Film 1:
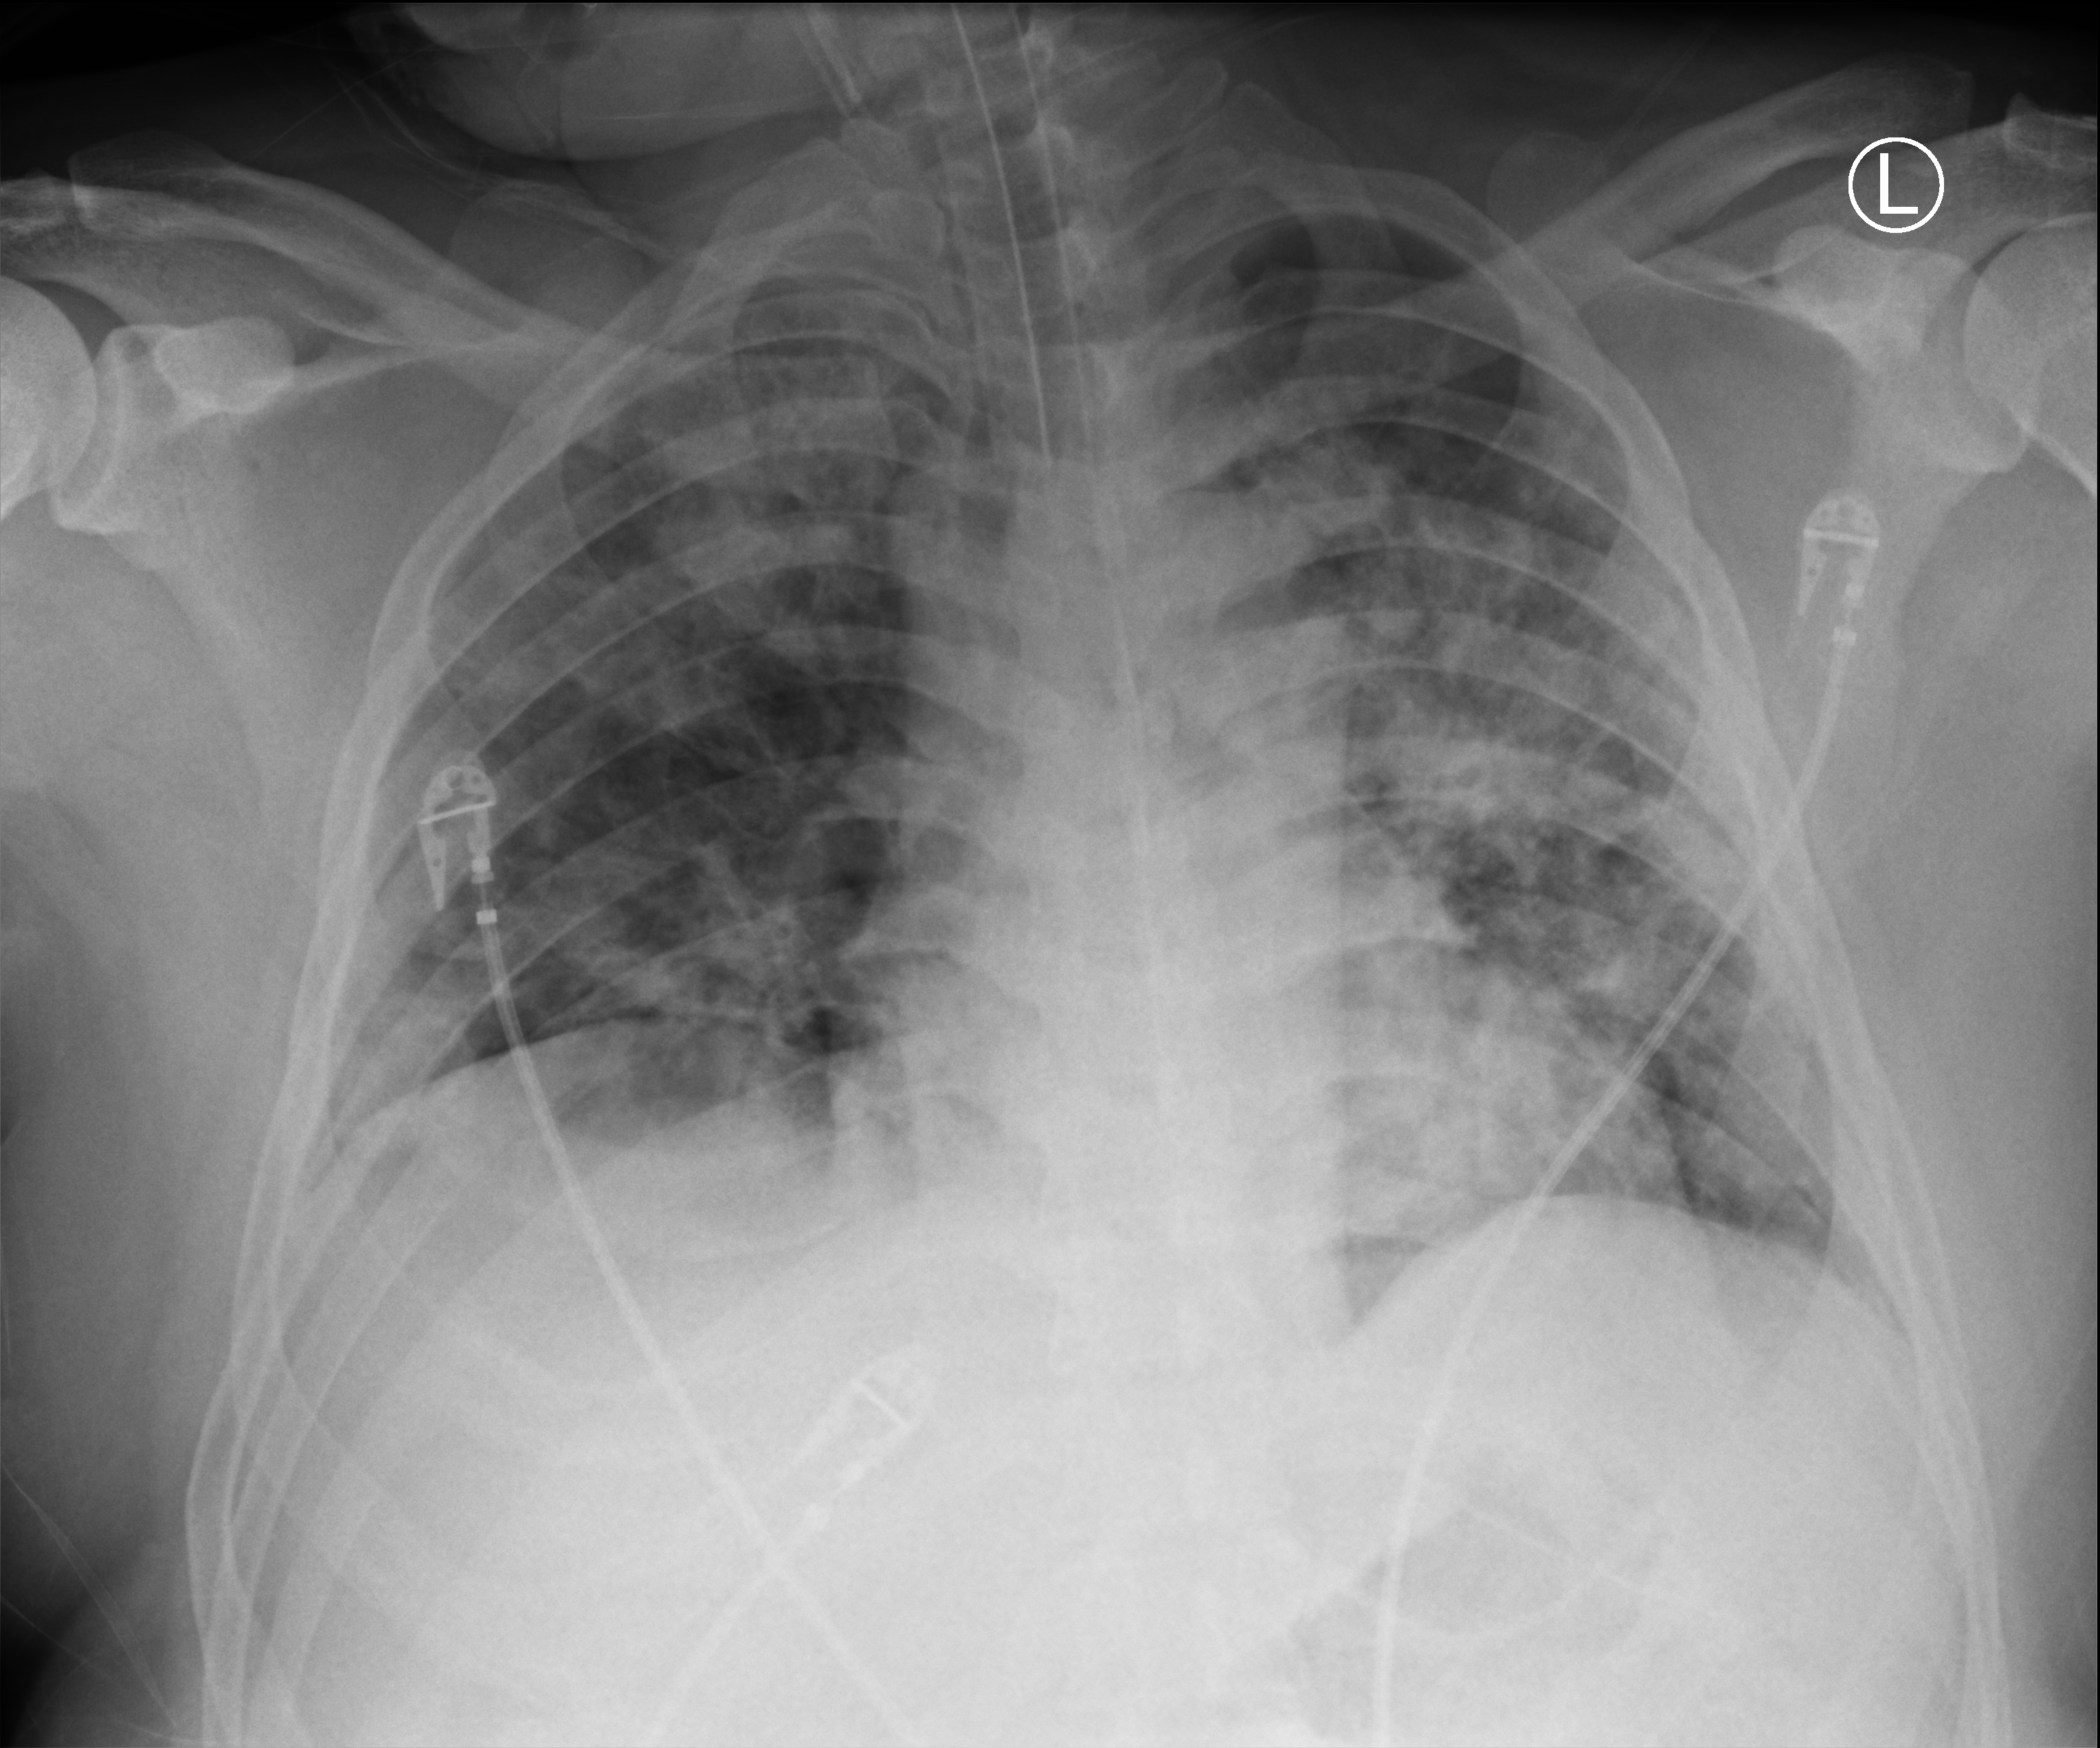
Frontal chest radiograph.
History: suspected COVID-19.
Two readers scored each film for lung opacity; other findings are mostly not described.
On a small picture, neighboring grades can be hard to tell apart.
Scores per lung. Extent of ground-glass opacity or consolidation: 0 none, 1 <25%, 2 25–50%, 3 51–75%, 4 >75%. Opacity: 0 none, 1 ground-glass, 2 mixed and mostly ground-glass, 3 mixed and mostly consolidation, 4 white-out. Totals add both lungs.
Reader 1: extent right 4, left 3 (total 7); opacity right 3, left 3 (total 6).
Reader 2: extent right 4, left 4 (total 8); opacity right 2, left 2 (total 4).
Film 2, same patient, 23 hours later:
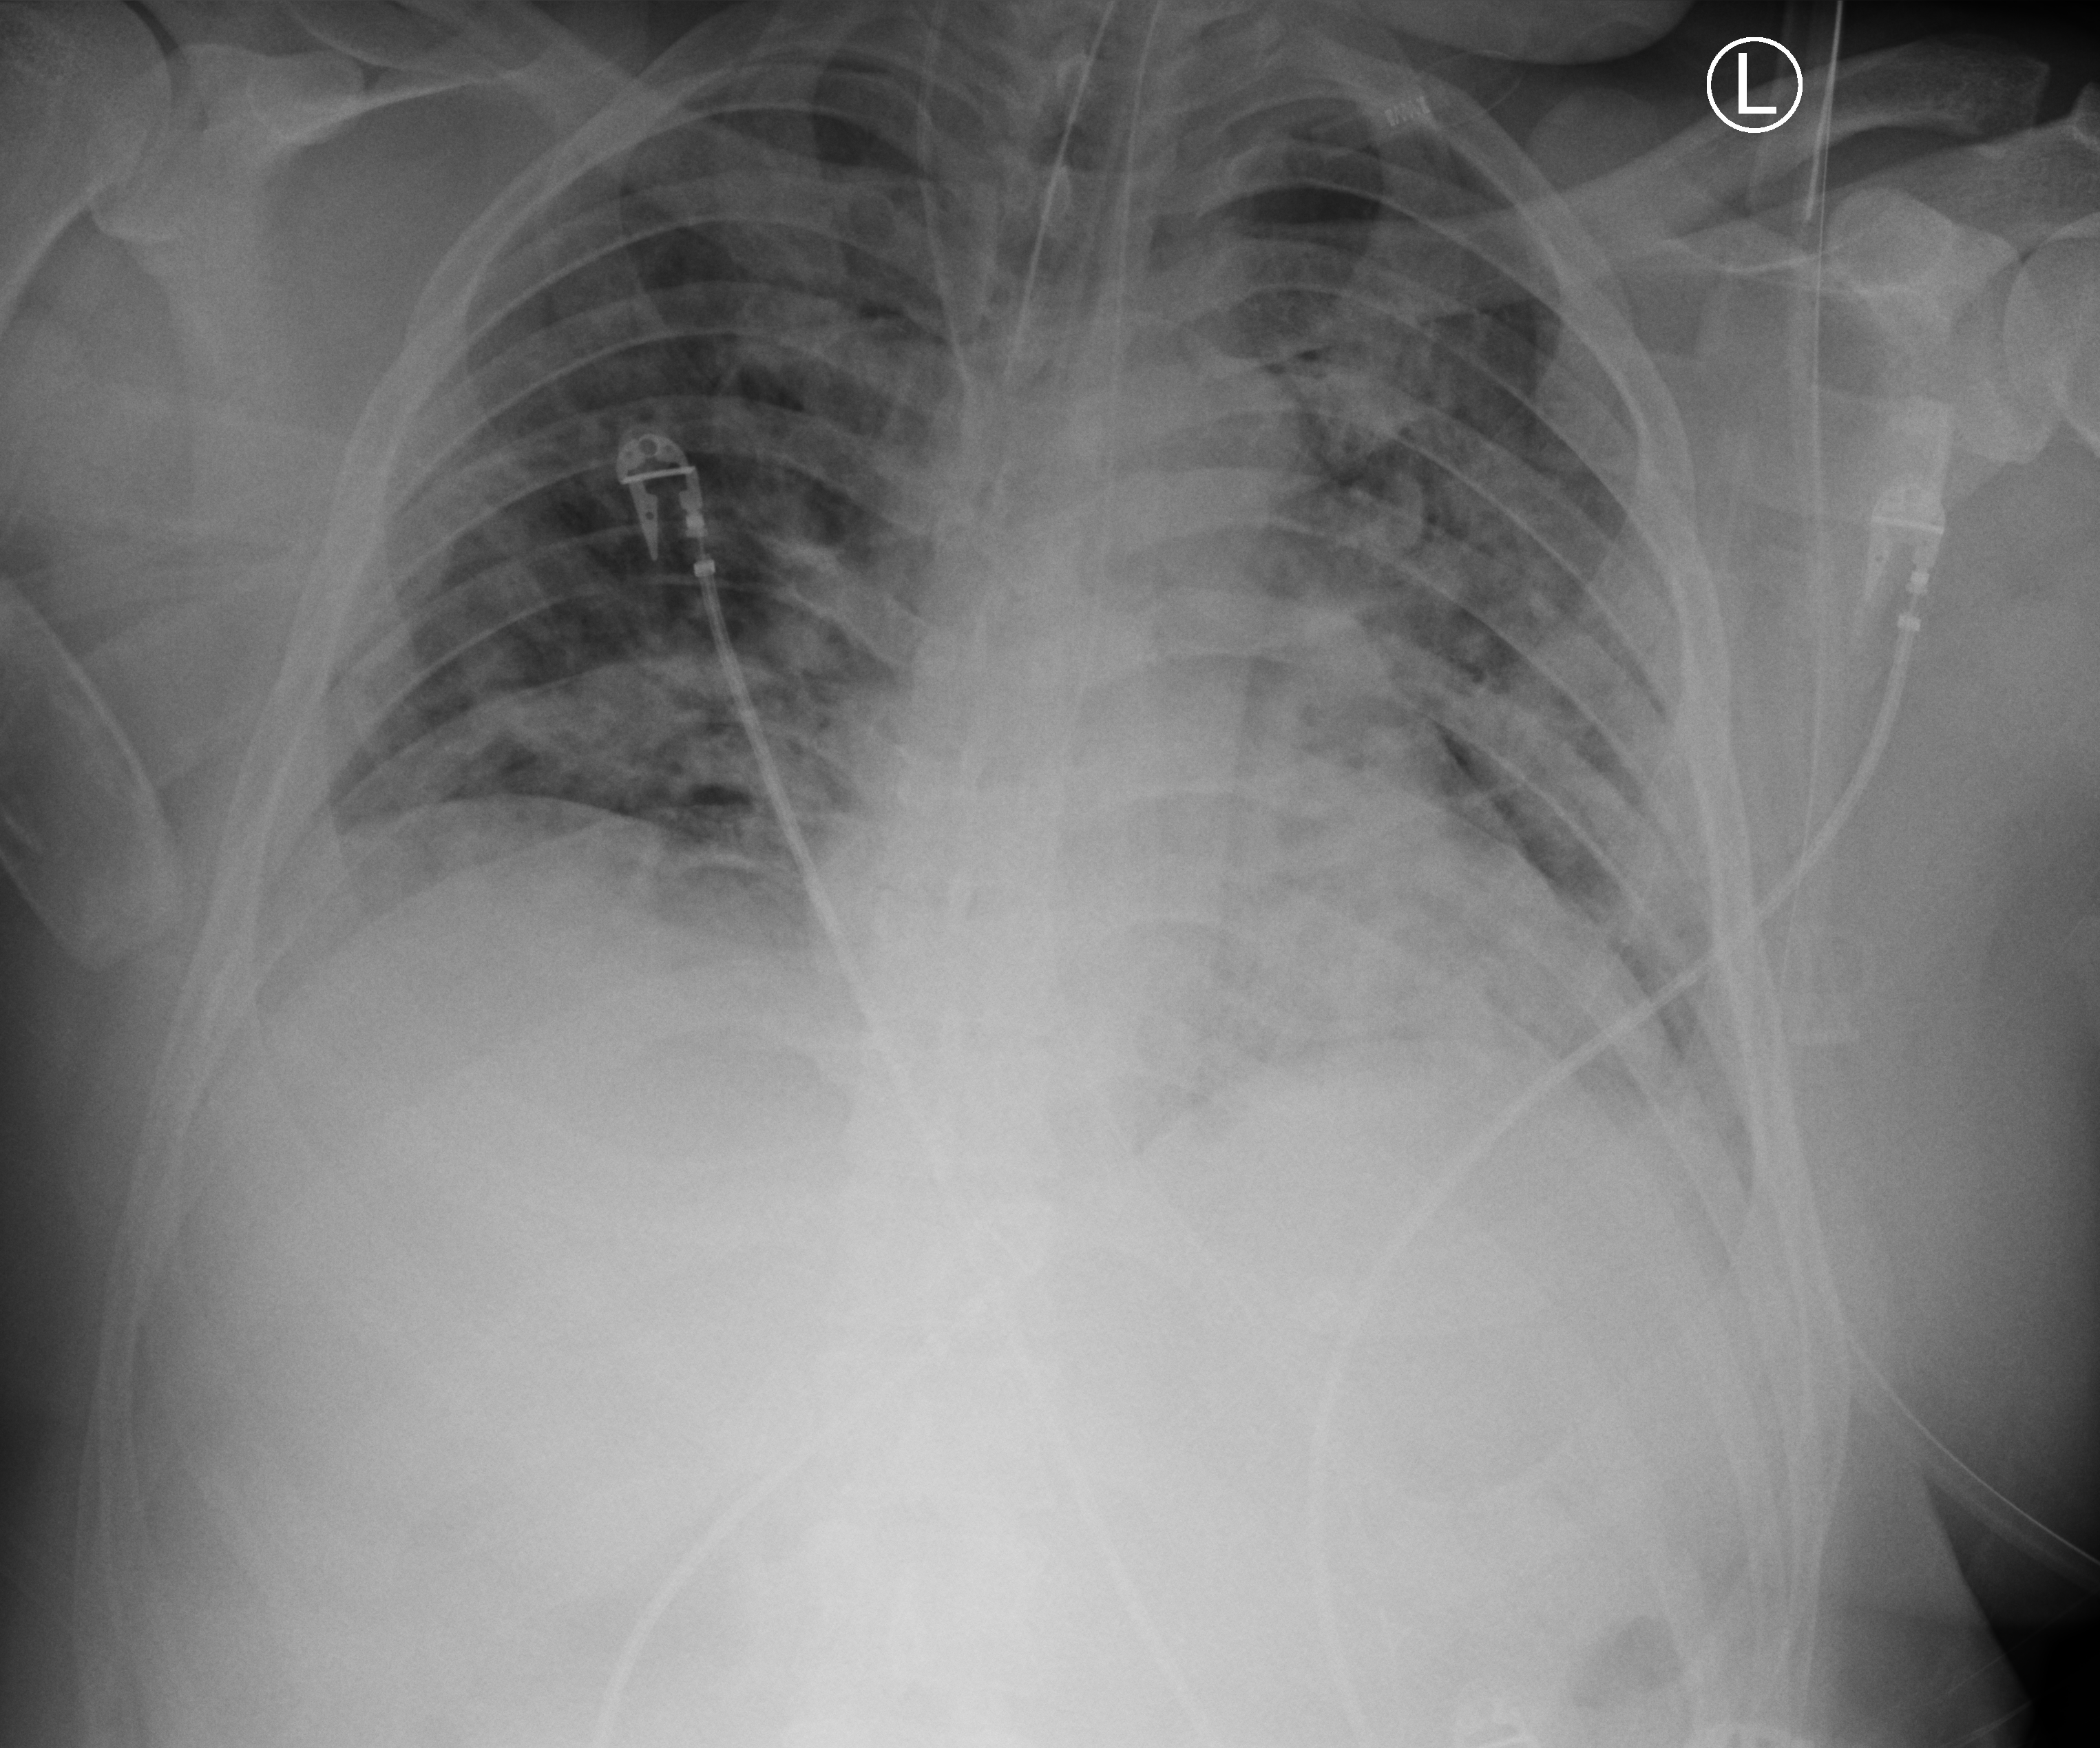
Reader 1: extent right 4, left 4 (total 8); opacity right 3, left 3 (total 6).
Reader 2: extent right 4, left 4 (total 8); opacity right 2, left 2 (total 4).
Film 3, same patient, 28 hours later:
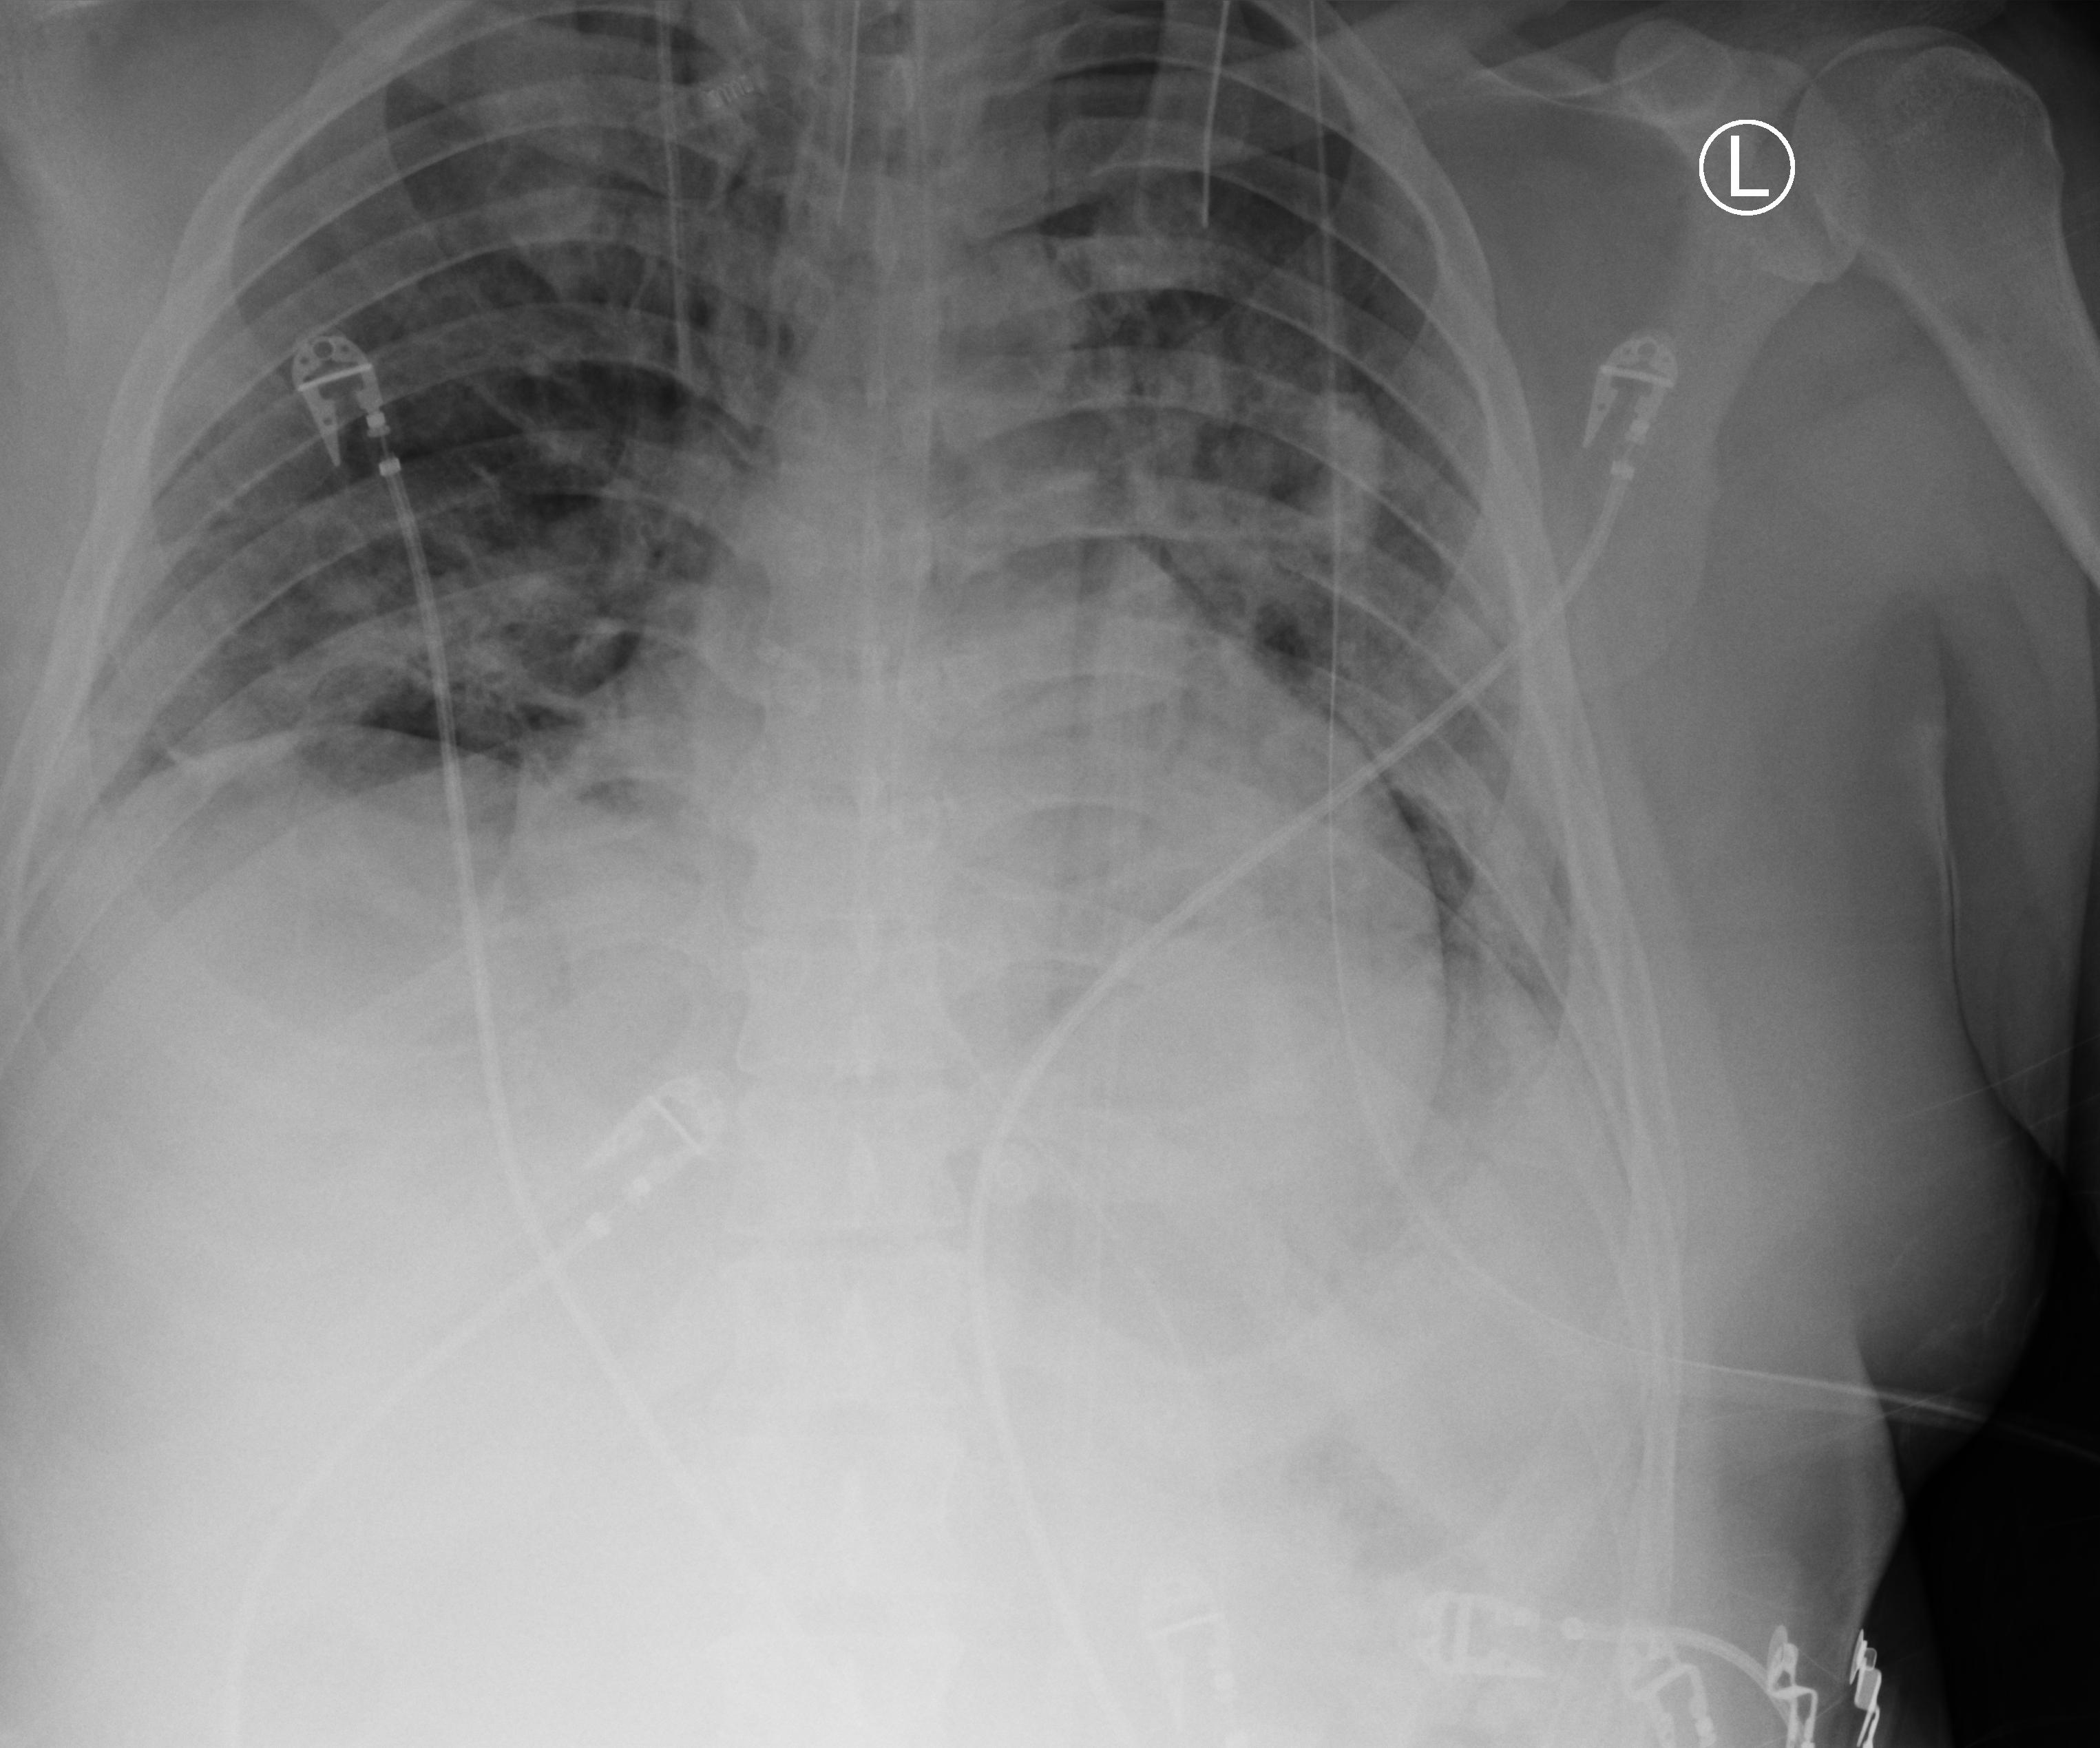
Reader 1: extent right 3, left 3 (total 6); opacity right 3, left 3 (total 6).
Reader 2: extent right 4, left 4 (total 8); opacity right 2, left 2 (total 4).
From the first film to the last, mean total extent fell from 7.5 to 7 of 8.